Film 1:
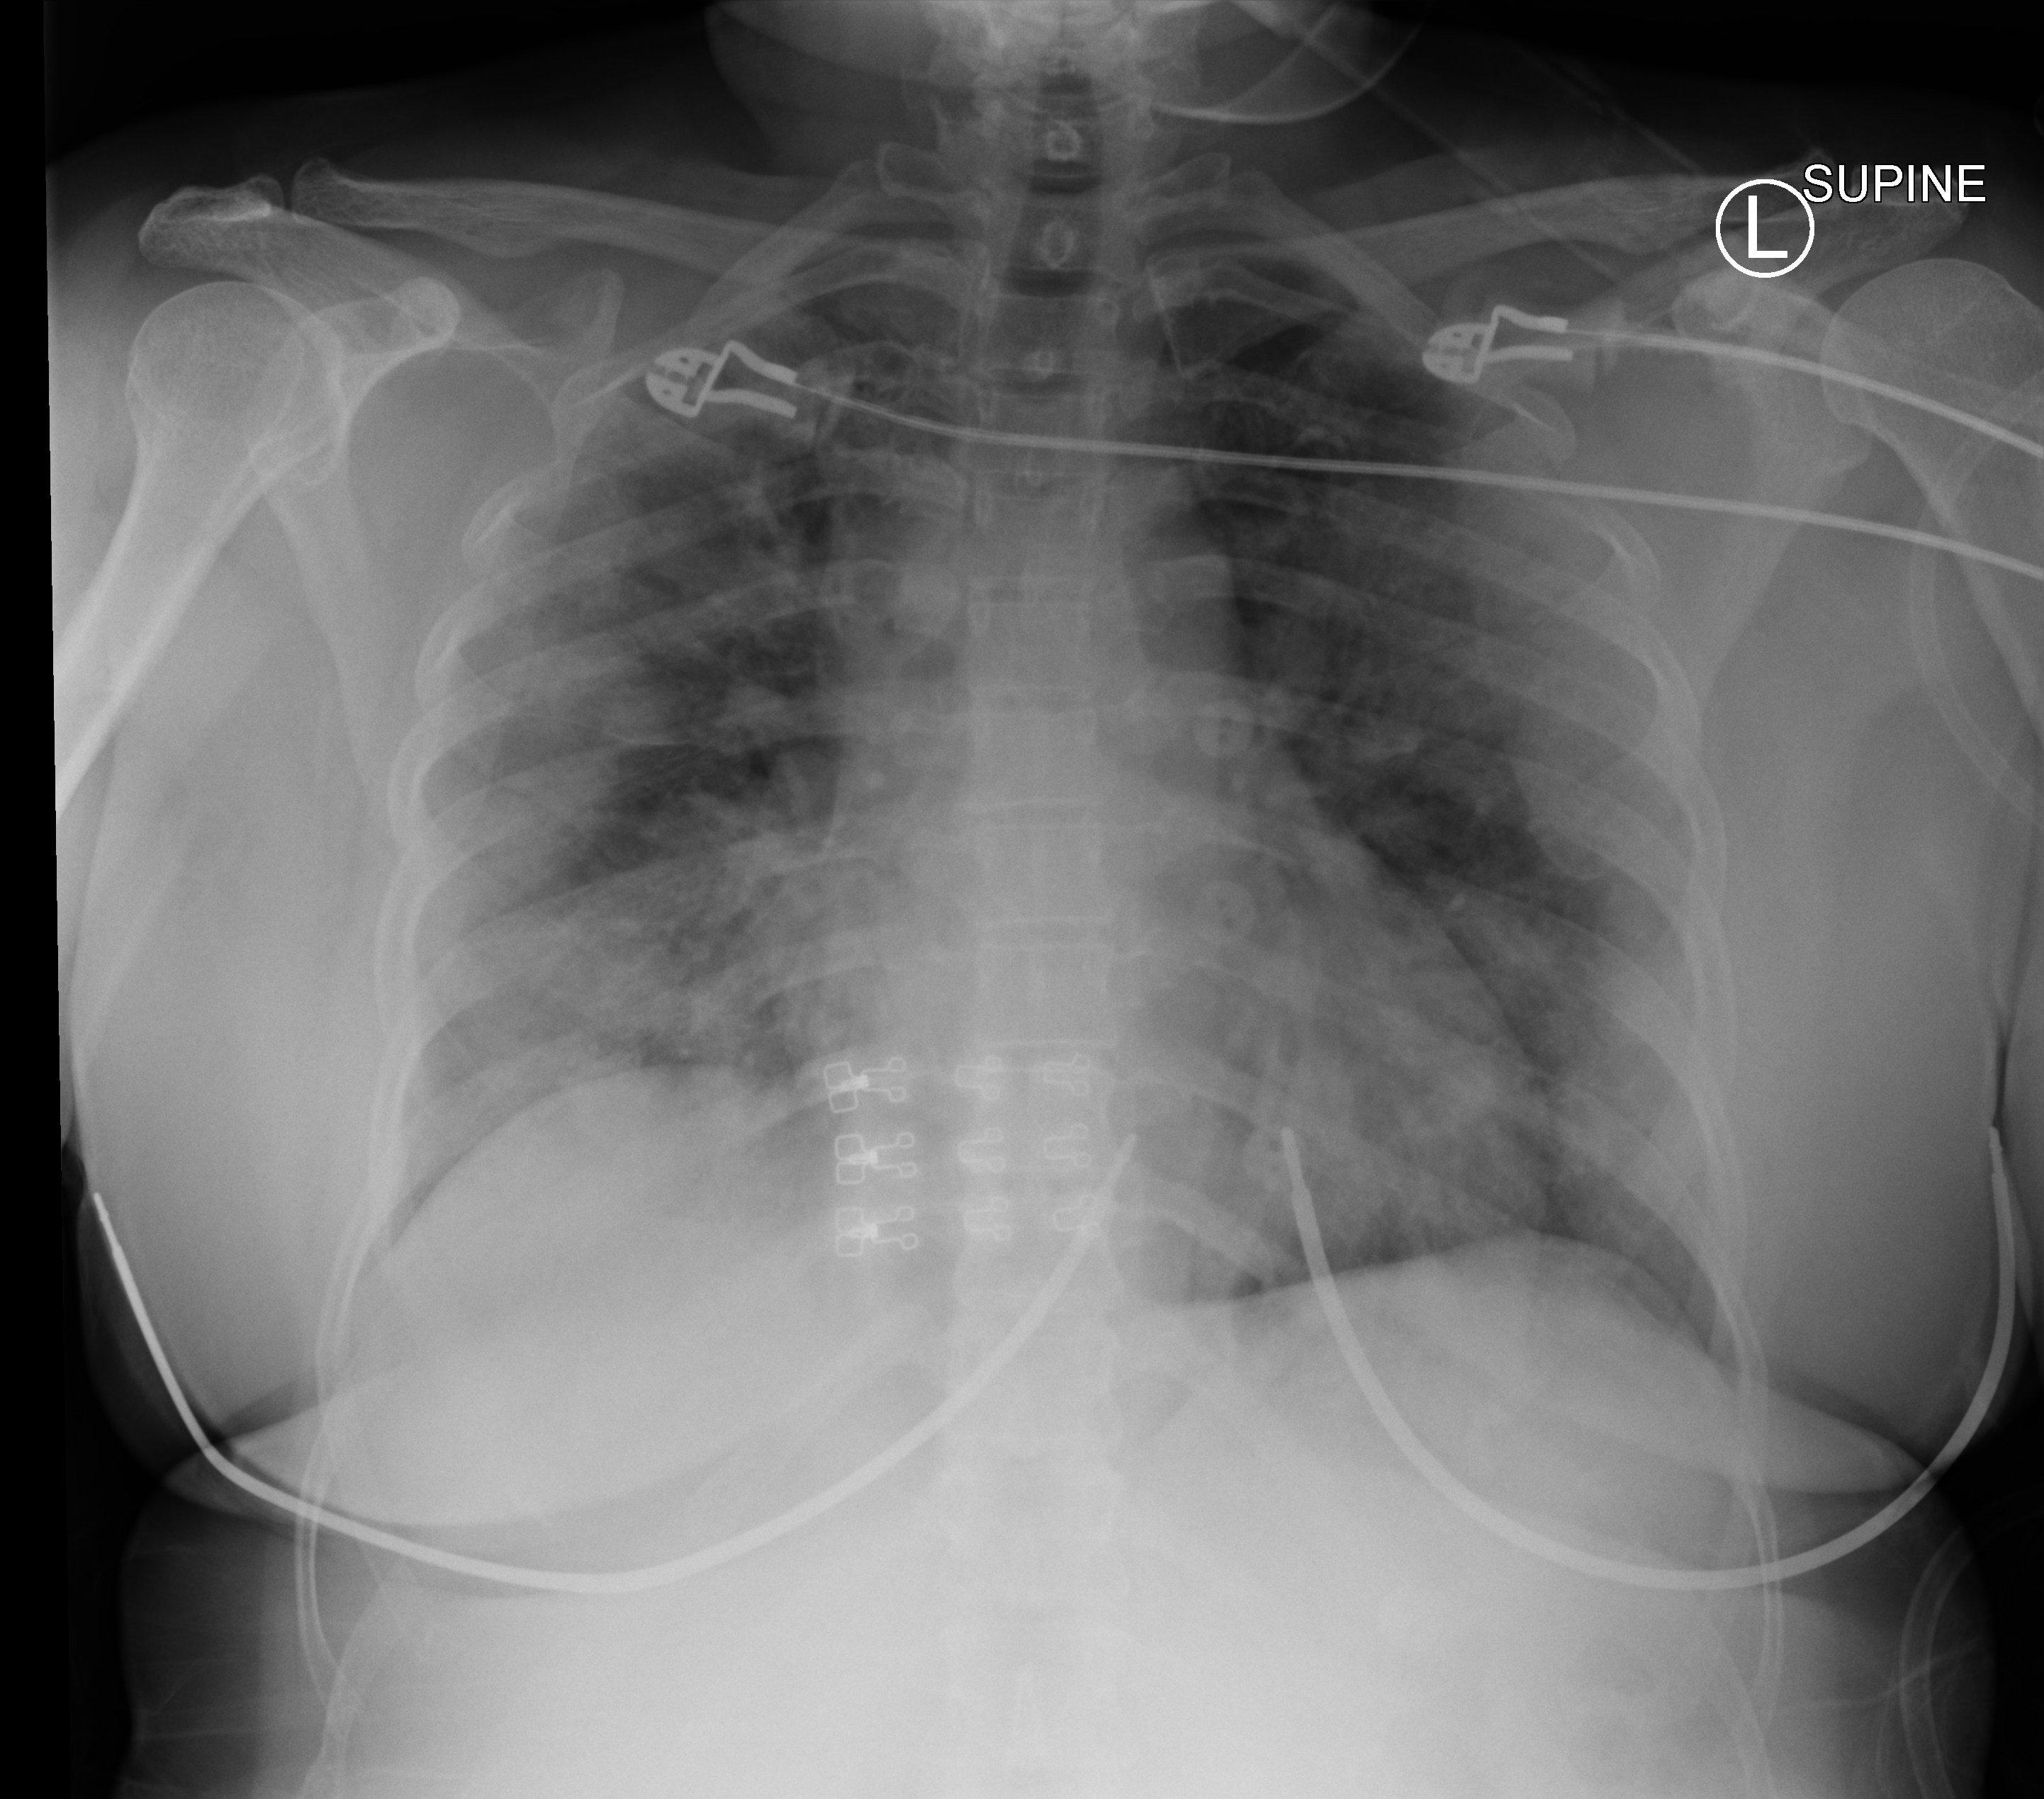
Frontal chest film.
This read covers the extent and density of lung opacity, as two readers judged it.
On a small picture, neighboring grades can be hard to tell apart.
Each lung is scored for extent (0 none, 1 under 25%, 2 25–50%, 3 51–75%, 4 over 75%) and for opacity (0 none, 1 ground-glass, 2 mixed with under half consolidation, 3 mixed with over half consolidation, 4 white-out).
Reader 1: extent right 4, left 4 (total 8); opacity right 2, left 2 (total 4).
Reader 2: extent right 4, left 3 (total 7); opacity right 2, left 2 (total 4).
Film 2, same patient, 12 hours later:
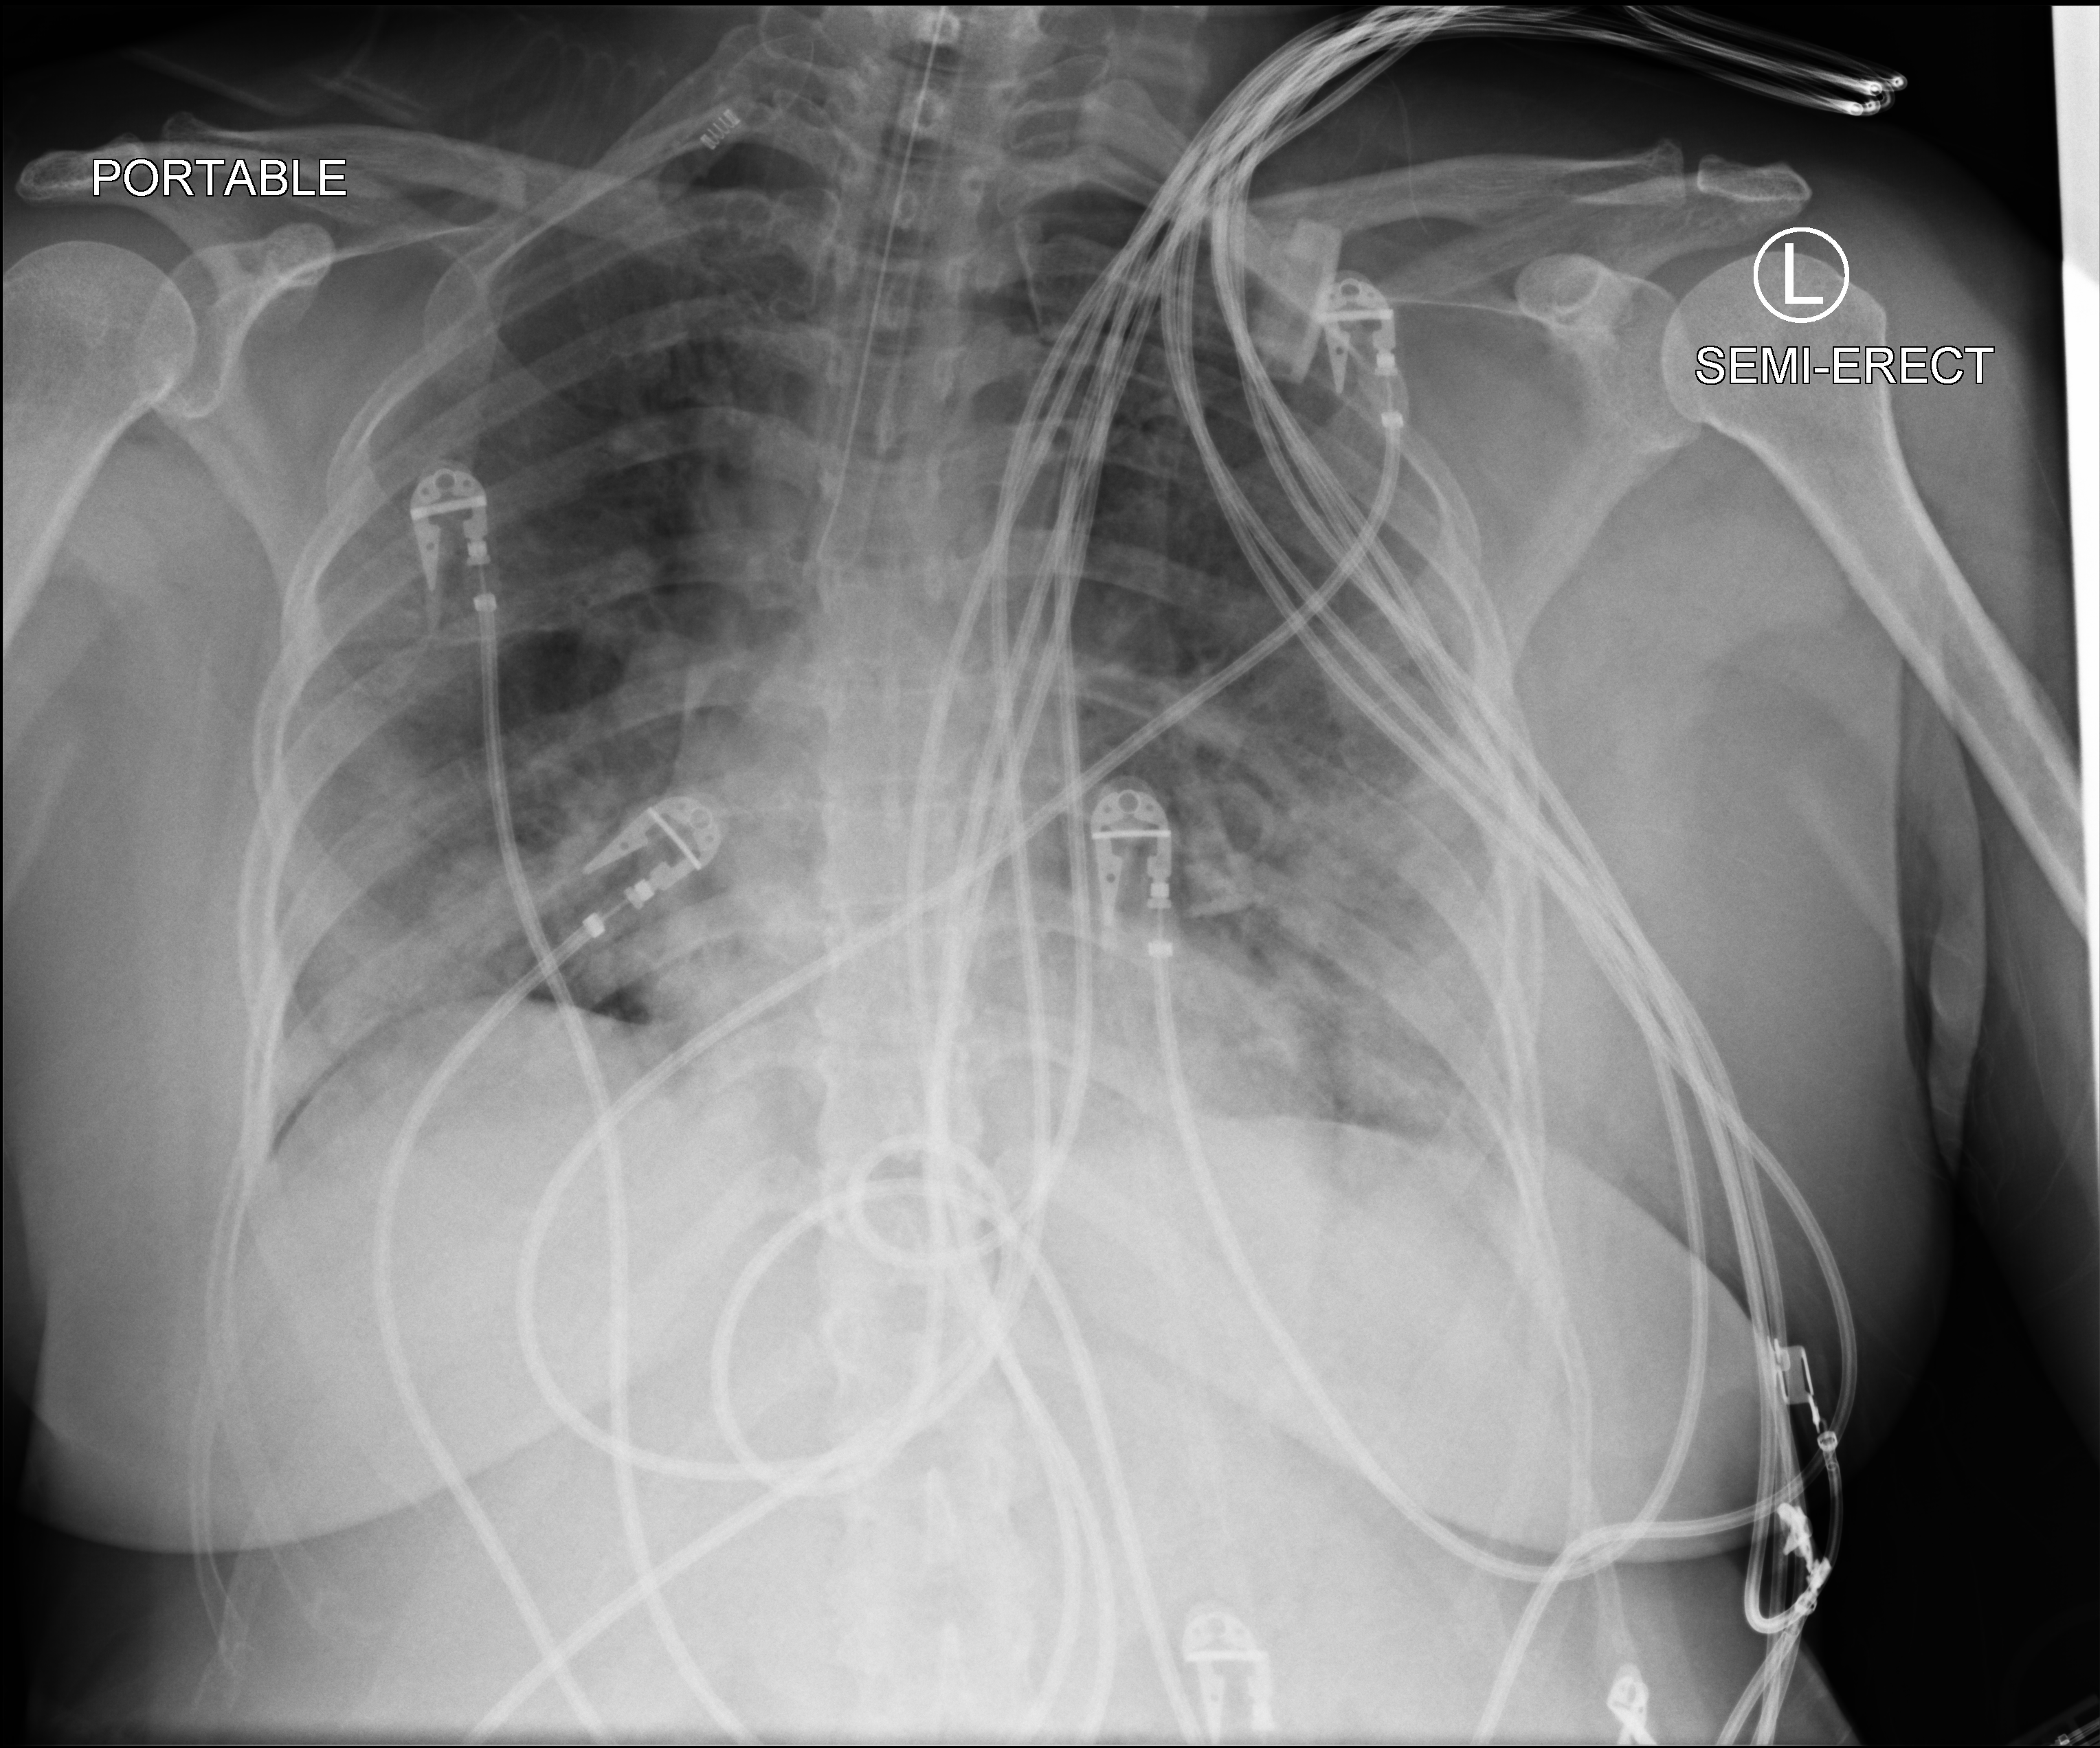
Reader 1: extent right 4, left 4 (total 8); opacity right 2, left 2 (total 4).
Reader 2: extent right 3, left 3 (total 6); opacity right 2, left 2 (total 4).
Note: nasogastric tube present.
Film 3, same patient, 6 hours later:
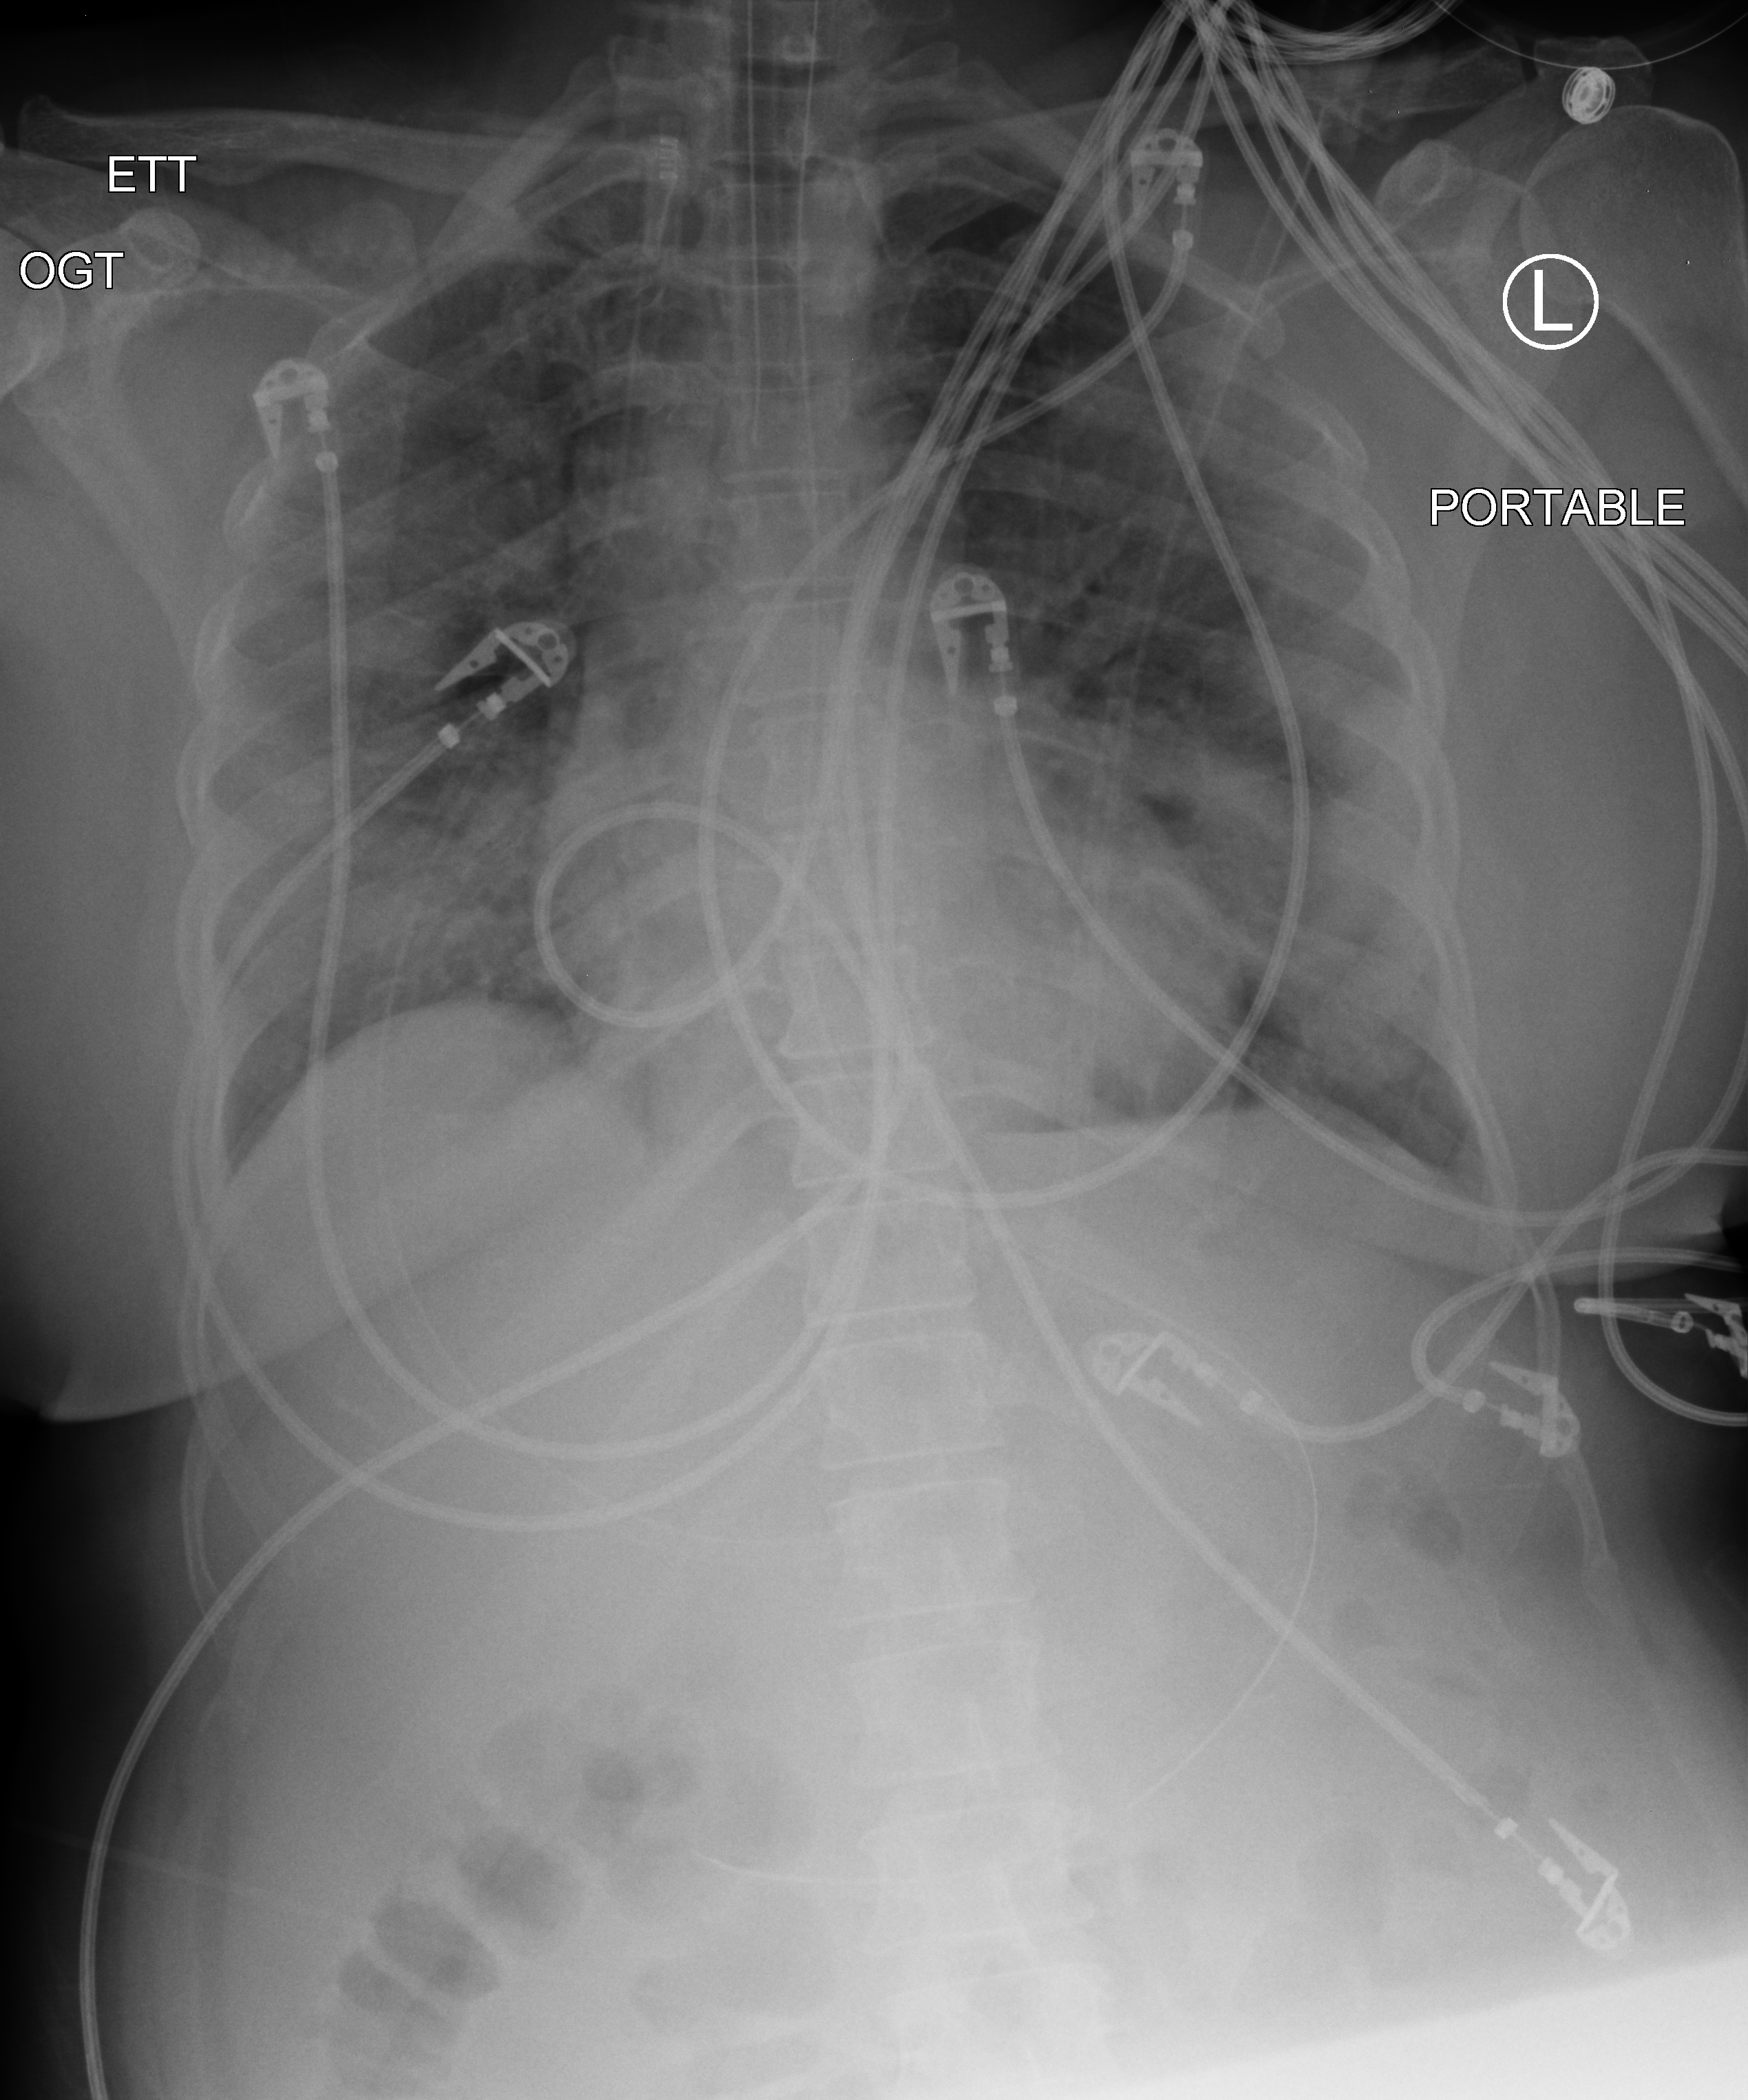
Reader 1: extent right 4, left 4 (total 8); opacity right 2, left 2 (total 4).
Reader 2: extent right 3, left 3 (total 6); opacity right 2, left 2 (total 4).
From the first film to the last, mean total extent fell from 7.5 to 7 of 8.